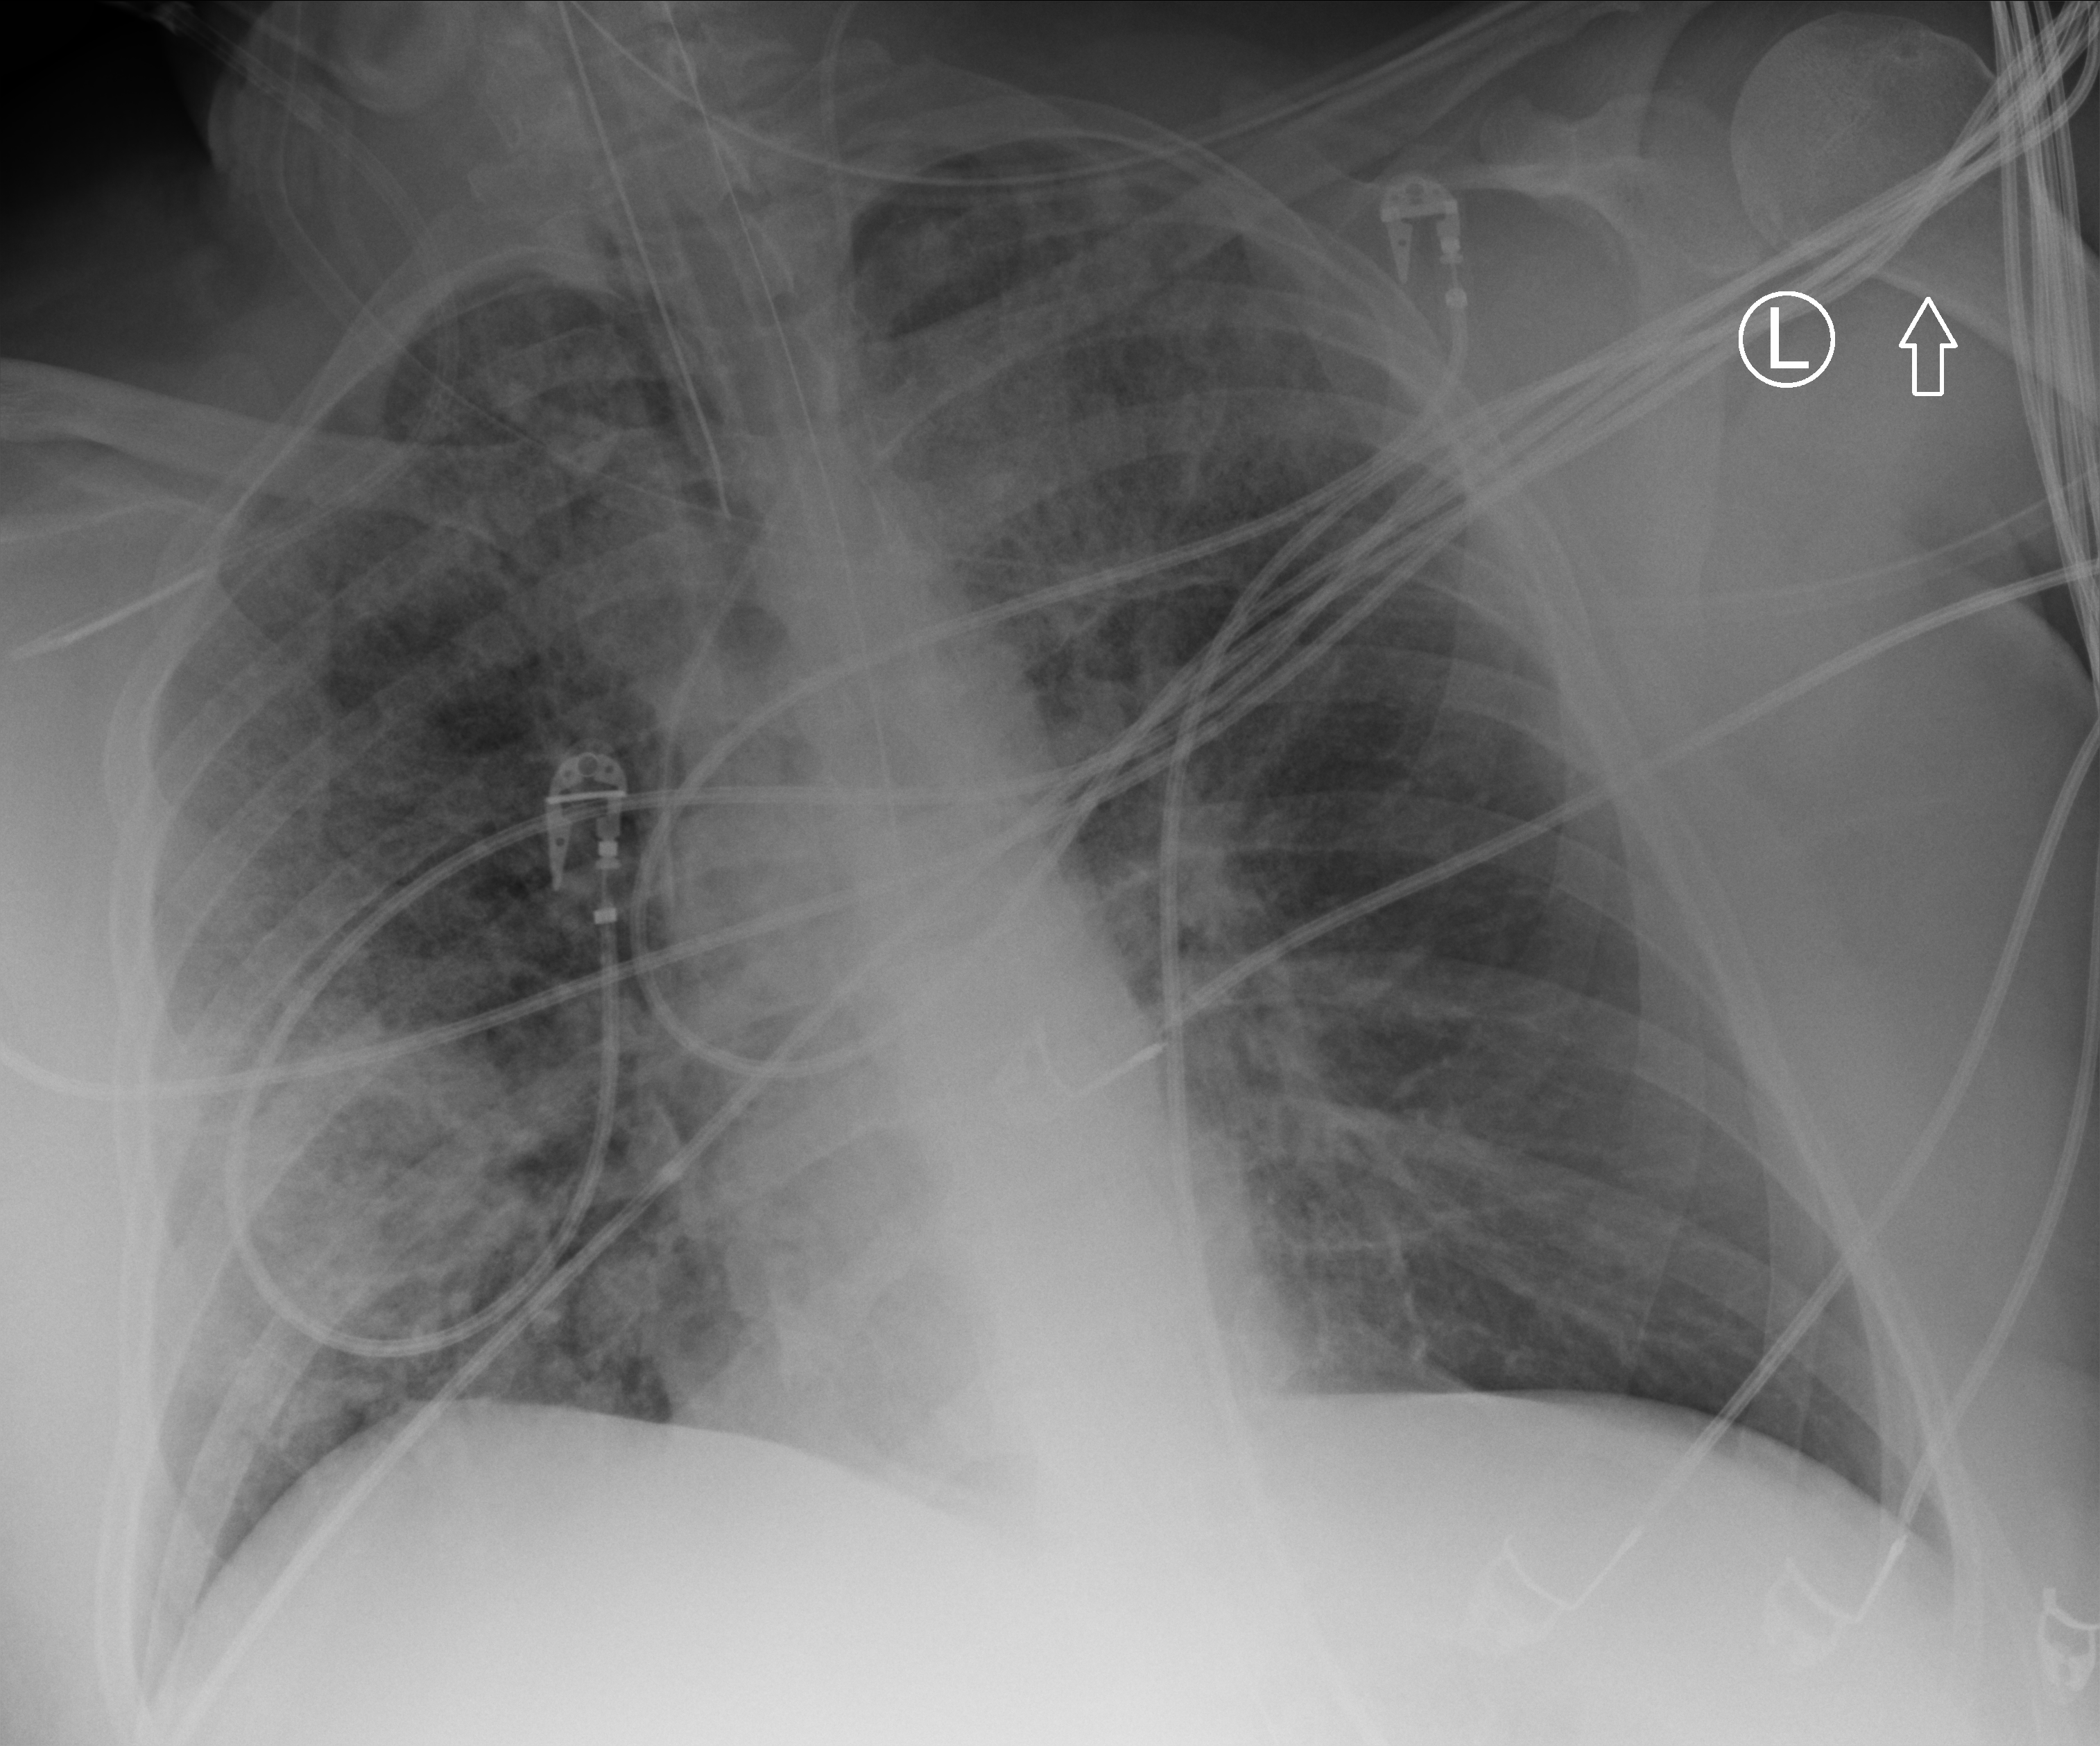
Chest X-ray, frontal view.
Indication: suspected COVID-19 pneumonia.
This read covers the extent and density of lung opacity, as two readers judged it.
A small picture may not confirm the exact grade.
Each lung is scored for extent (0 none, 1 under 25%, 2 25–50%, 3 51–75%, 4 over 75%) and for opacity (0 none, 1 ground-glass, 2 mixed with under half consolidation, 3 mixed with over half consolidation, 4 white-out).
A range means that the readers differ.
Right lung extent 3–4, opacity 2; left lung extent 2, opacity 1. Mean totals: extent 5.5 of 8, opacity 3 of 8.